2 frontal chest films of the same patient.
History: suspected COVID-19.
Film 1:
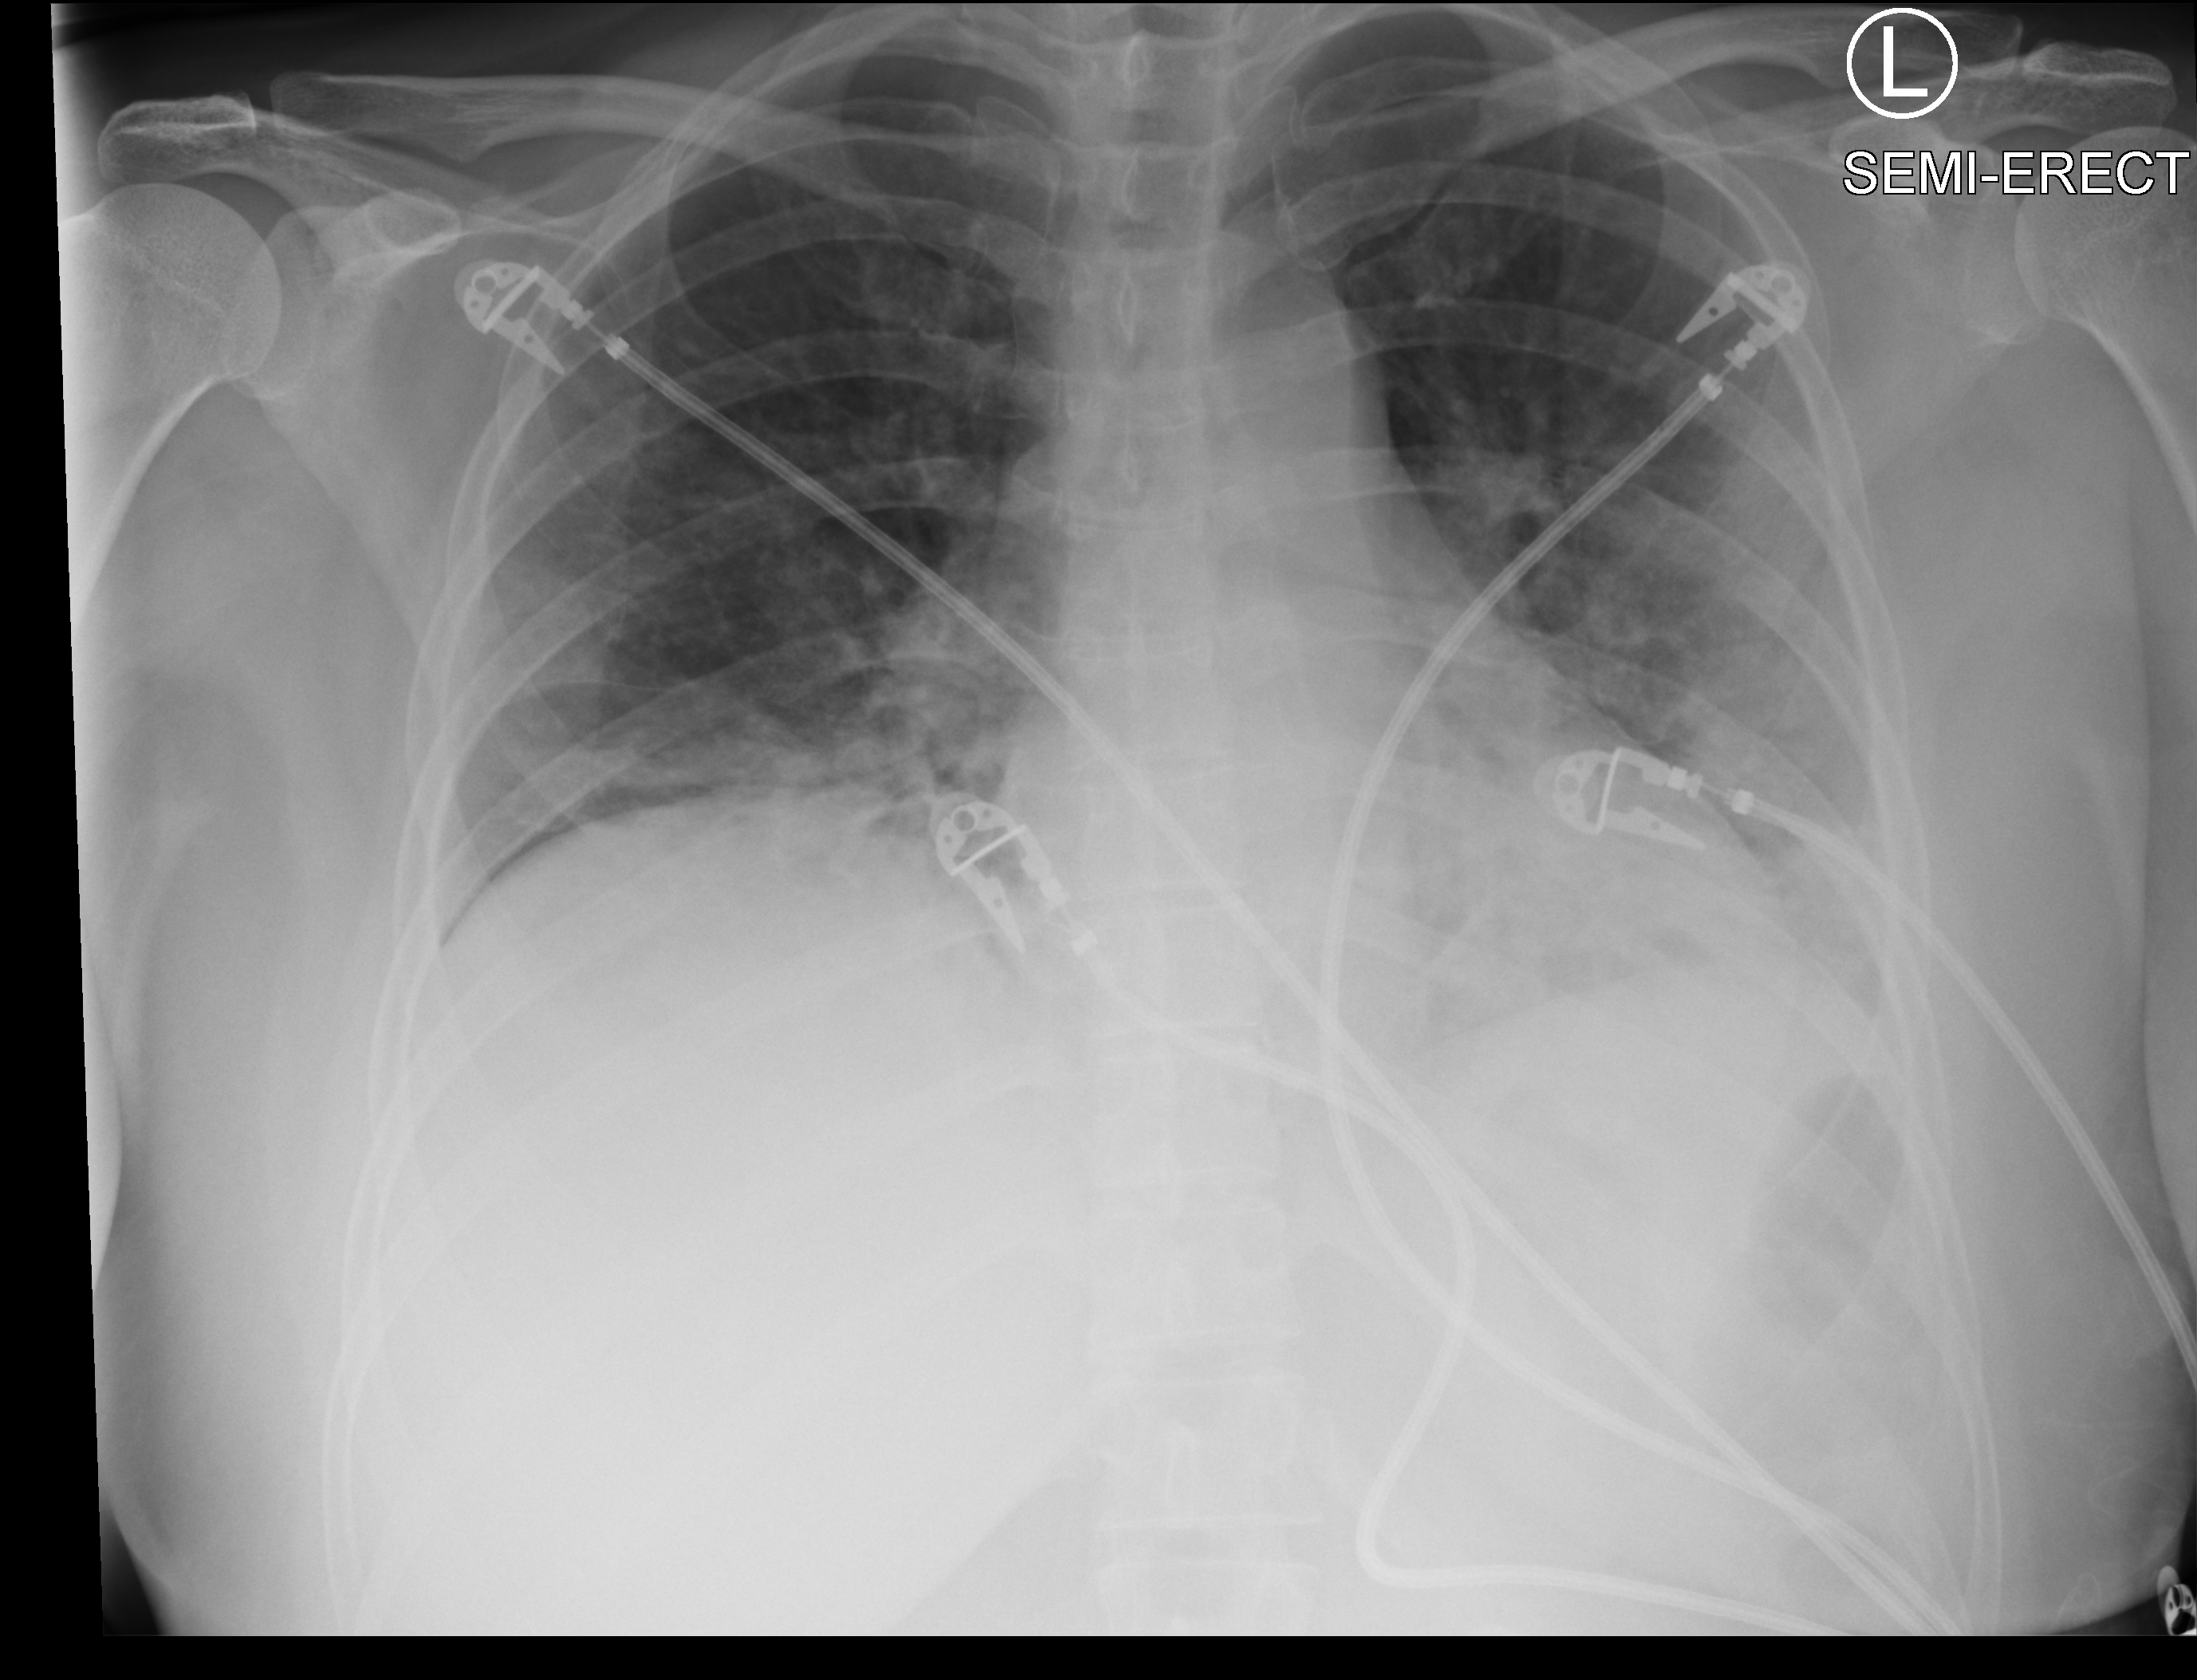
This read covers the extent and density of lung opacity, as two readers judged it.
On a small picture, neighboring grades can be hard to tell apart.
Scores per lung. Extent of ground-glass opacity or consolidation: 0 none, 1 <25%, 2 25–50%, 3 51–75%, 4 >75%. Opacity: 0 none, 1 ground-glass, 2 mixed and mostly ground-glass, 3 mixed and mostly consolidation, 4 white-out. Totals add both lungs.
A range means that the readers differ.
Right lung extent 1–2, opacity 2–3; left lung extent 2–3, opacity 3. Mean totals: extent 4 of 8, opacity 5.5 of 8.
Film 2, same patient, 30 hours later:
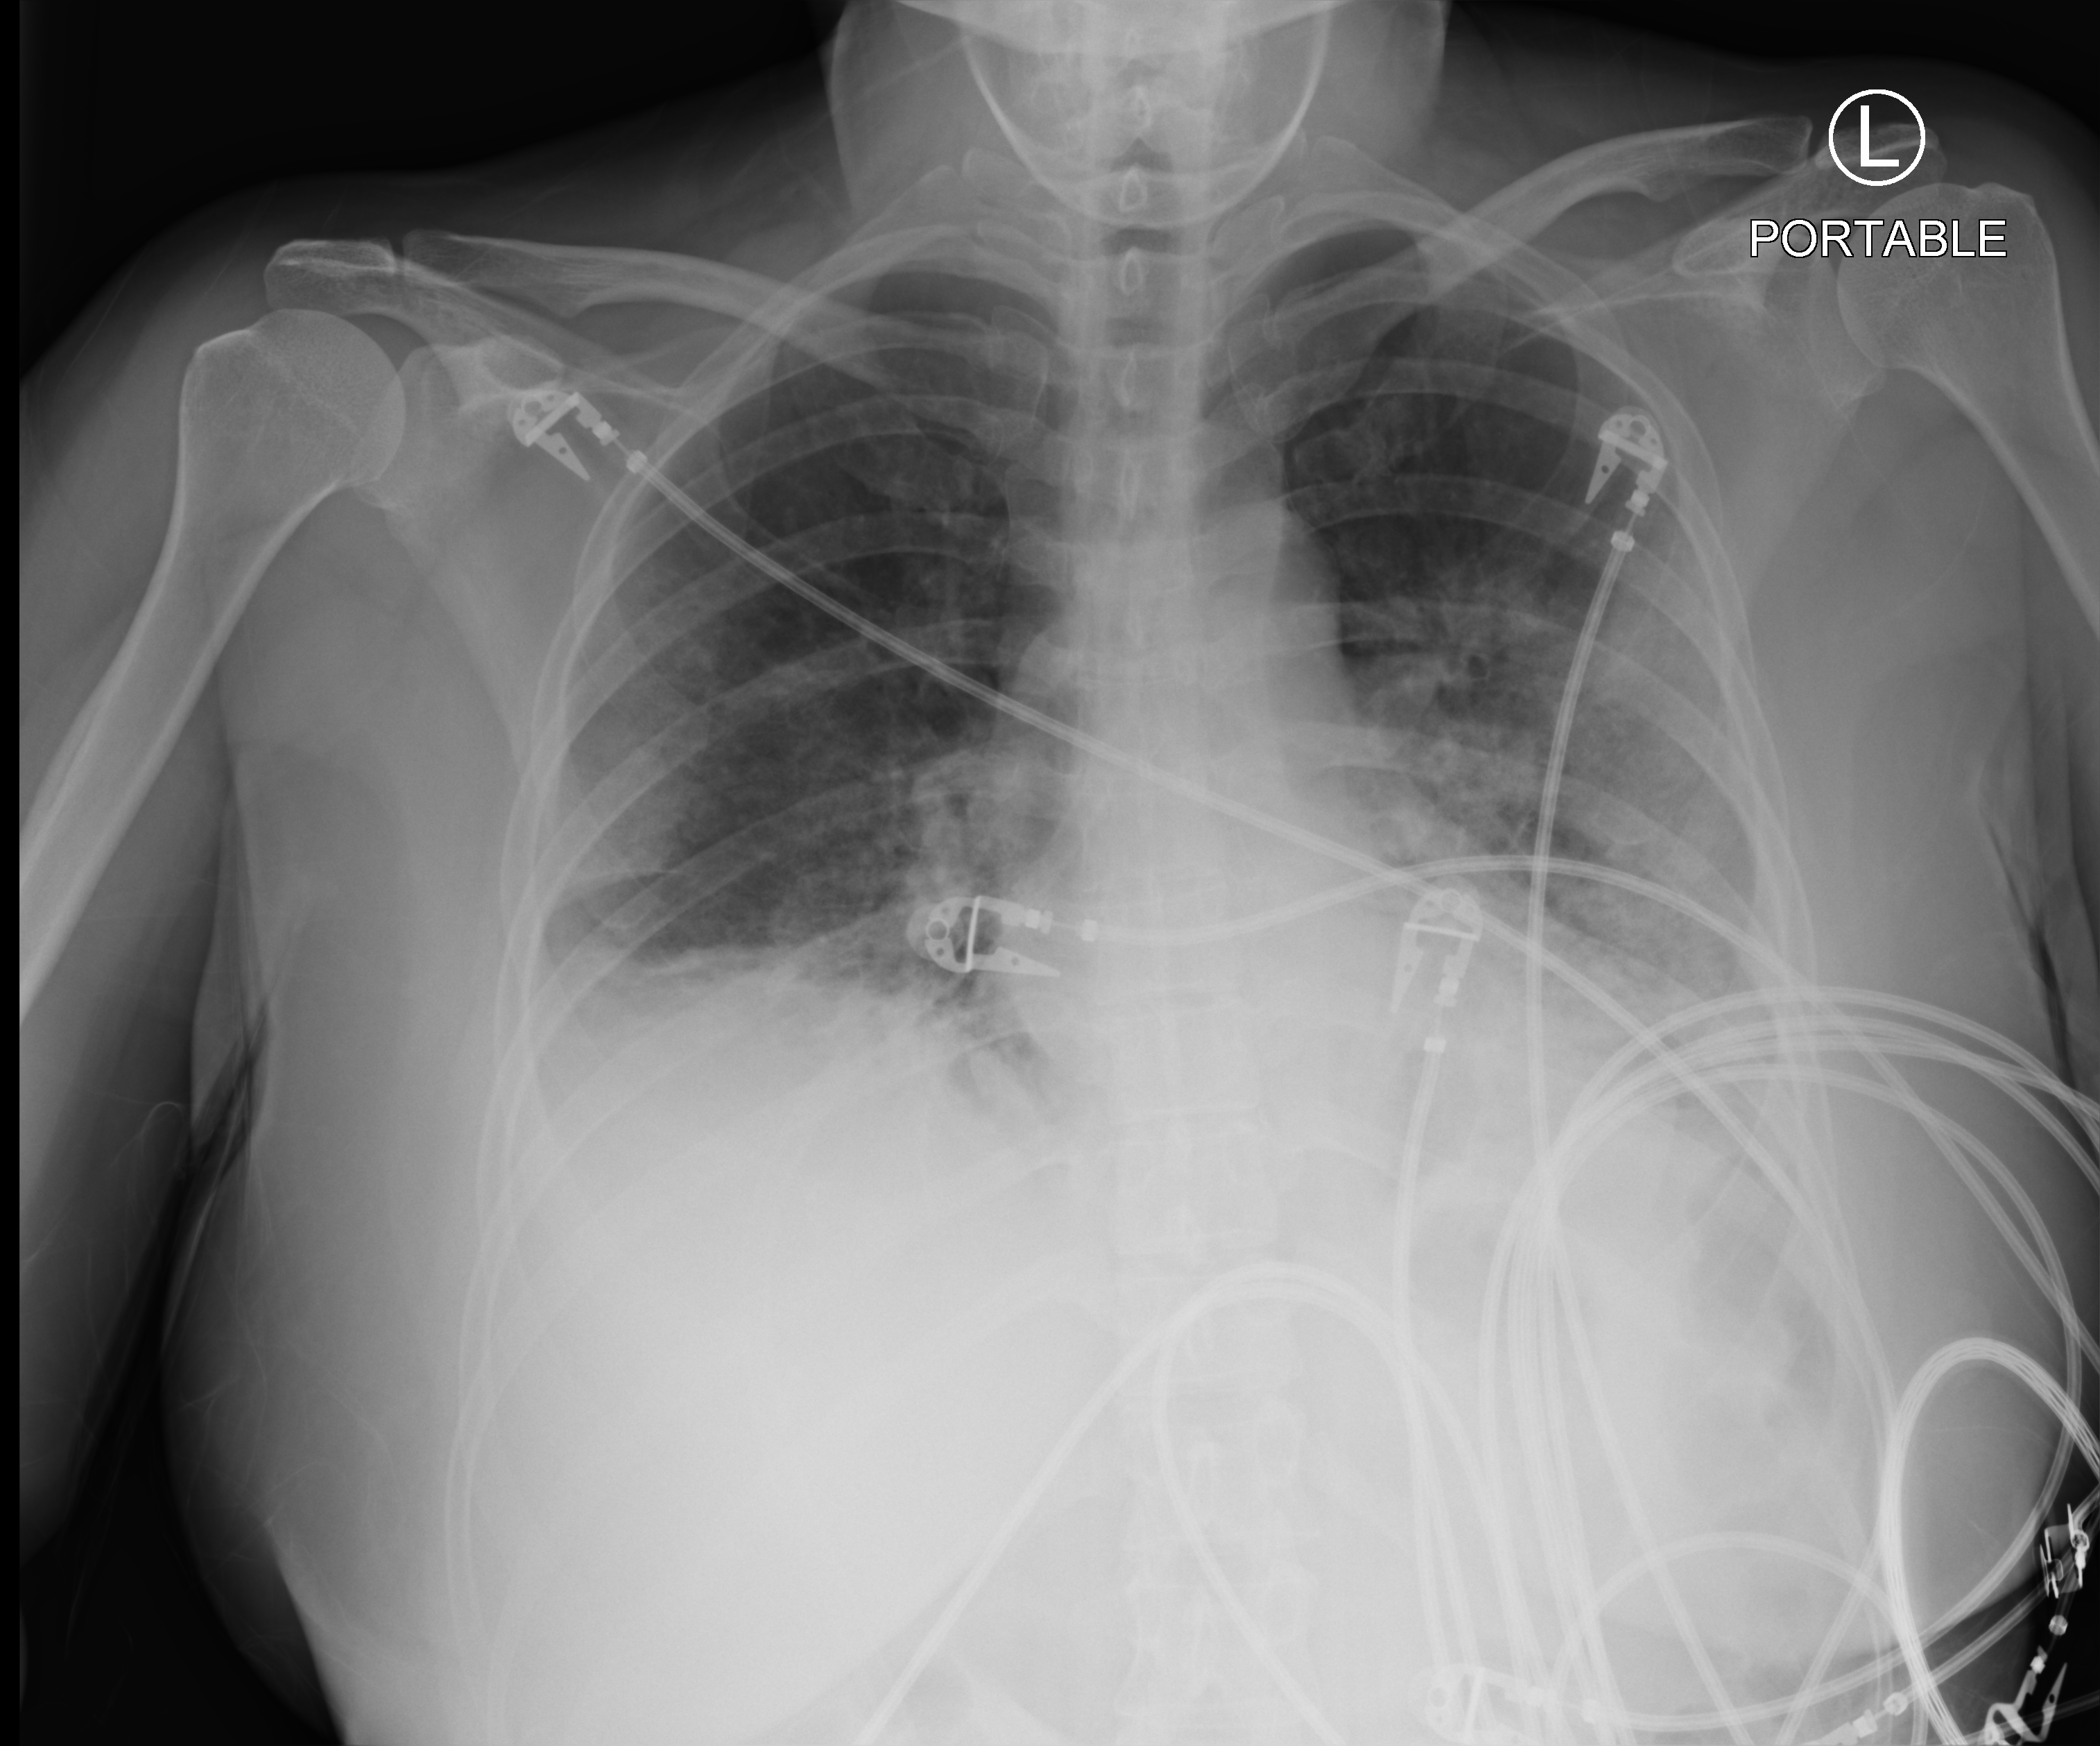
Right lung extent 1–2, opacity 2–3; left lung extent 2–3, opacity 3. Mean totals: extent 4 of 8, opacity 5.5 of 8.
Mean total extent is 4 of 8 on both the first and the last film.